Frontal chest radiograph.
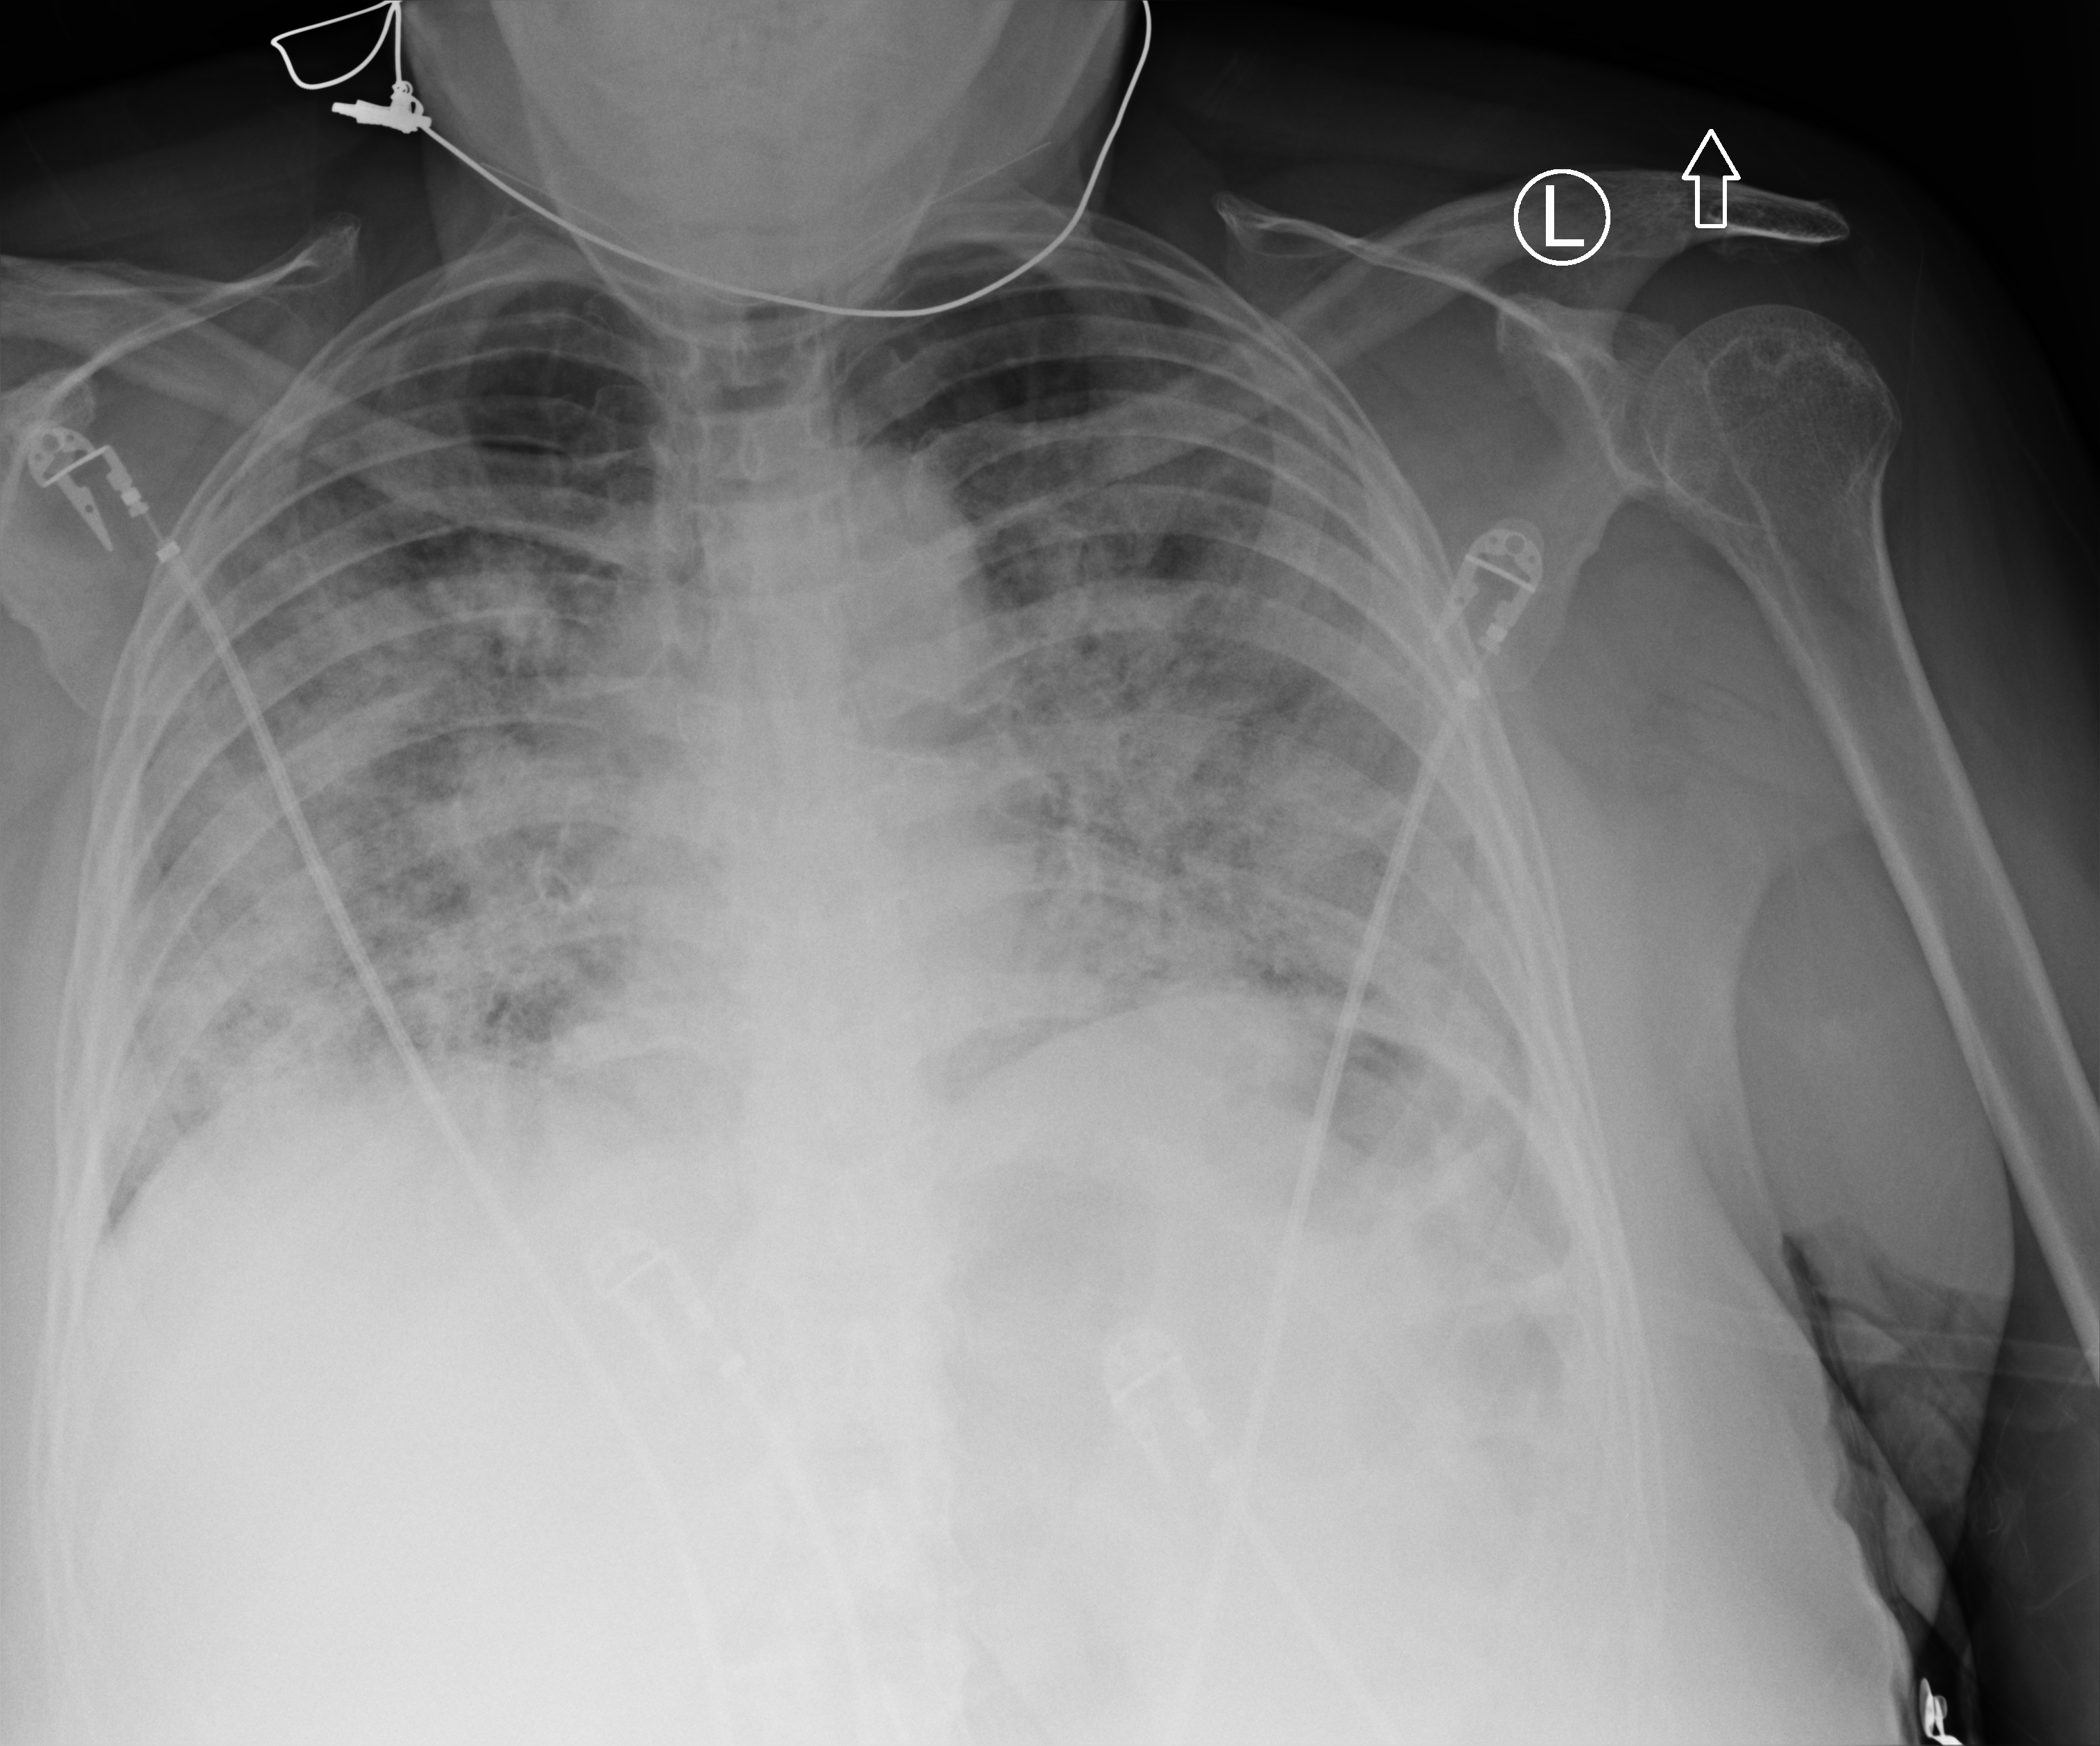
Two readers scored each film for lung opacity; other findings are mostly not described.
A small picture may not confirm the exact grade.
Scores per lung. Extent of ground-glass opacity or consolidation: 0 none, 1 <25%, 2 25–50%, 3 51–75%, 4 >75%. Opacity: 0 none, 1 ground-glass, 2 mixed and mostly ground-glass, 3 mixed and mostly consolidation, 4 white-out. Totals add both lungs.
{"reads": [{"right_extent": 4, "right_opacity": 3, "left_extent": 4, "left_opacity": 3}, {"right_extent": 3, "right_opacity": 3, "left_extent": 3, "left_opacity": 3}]}